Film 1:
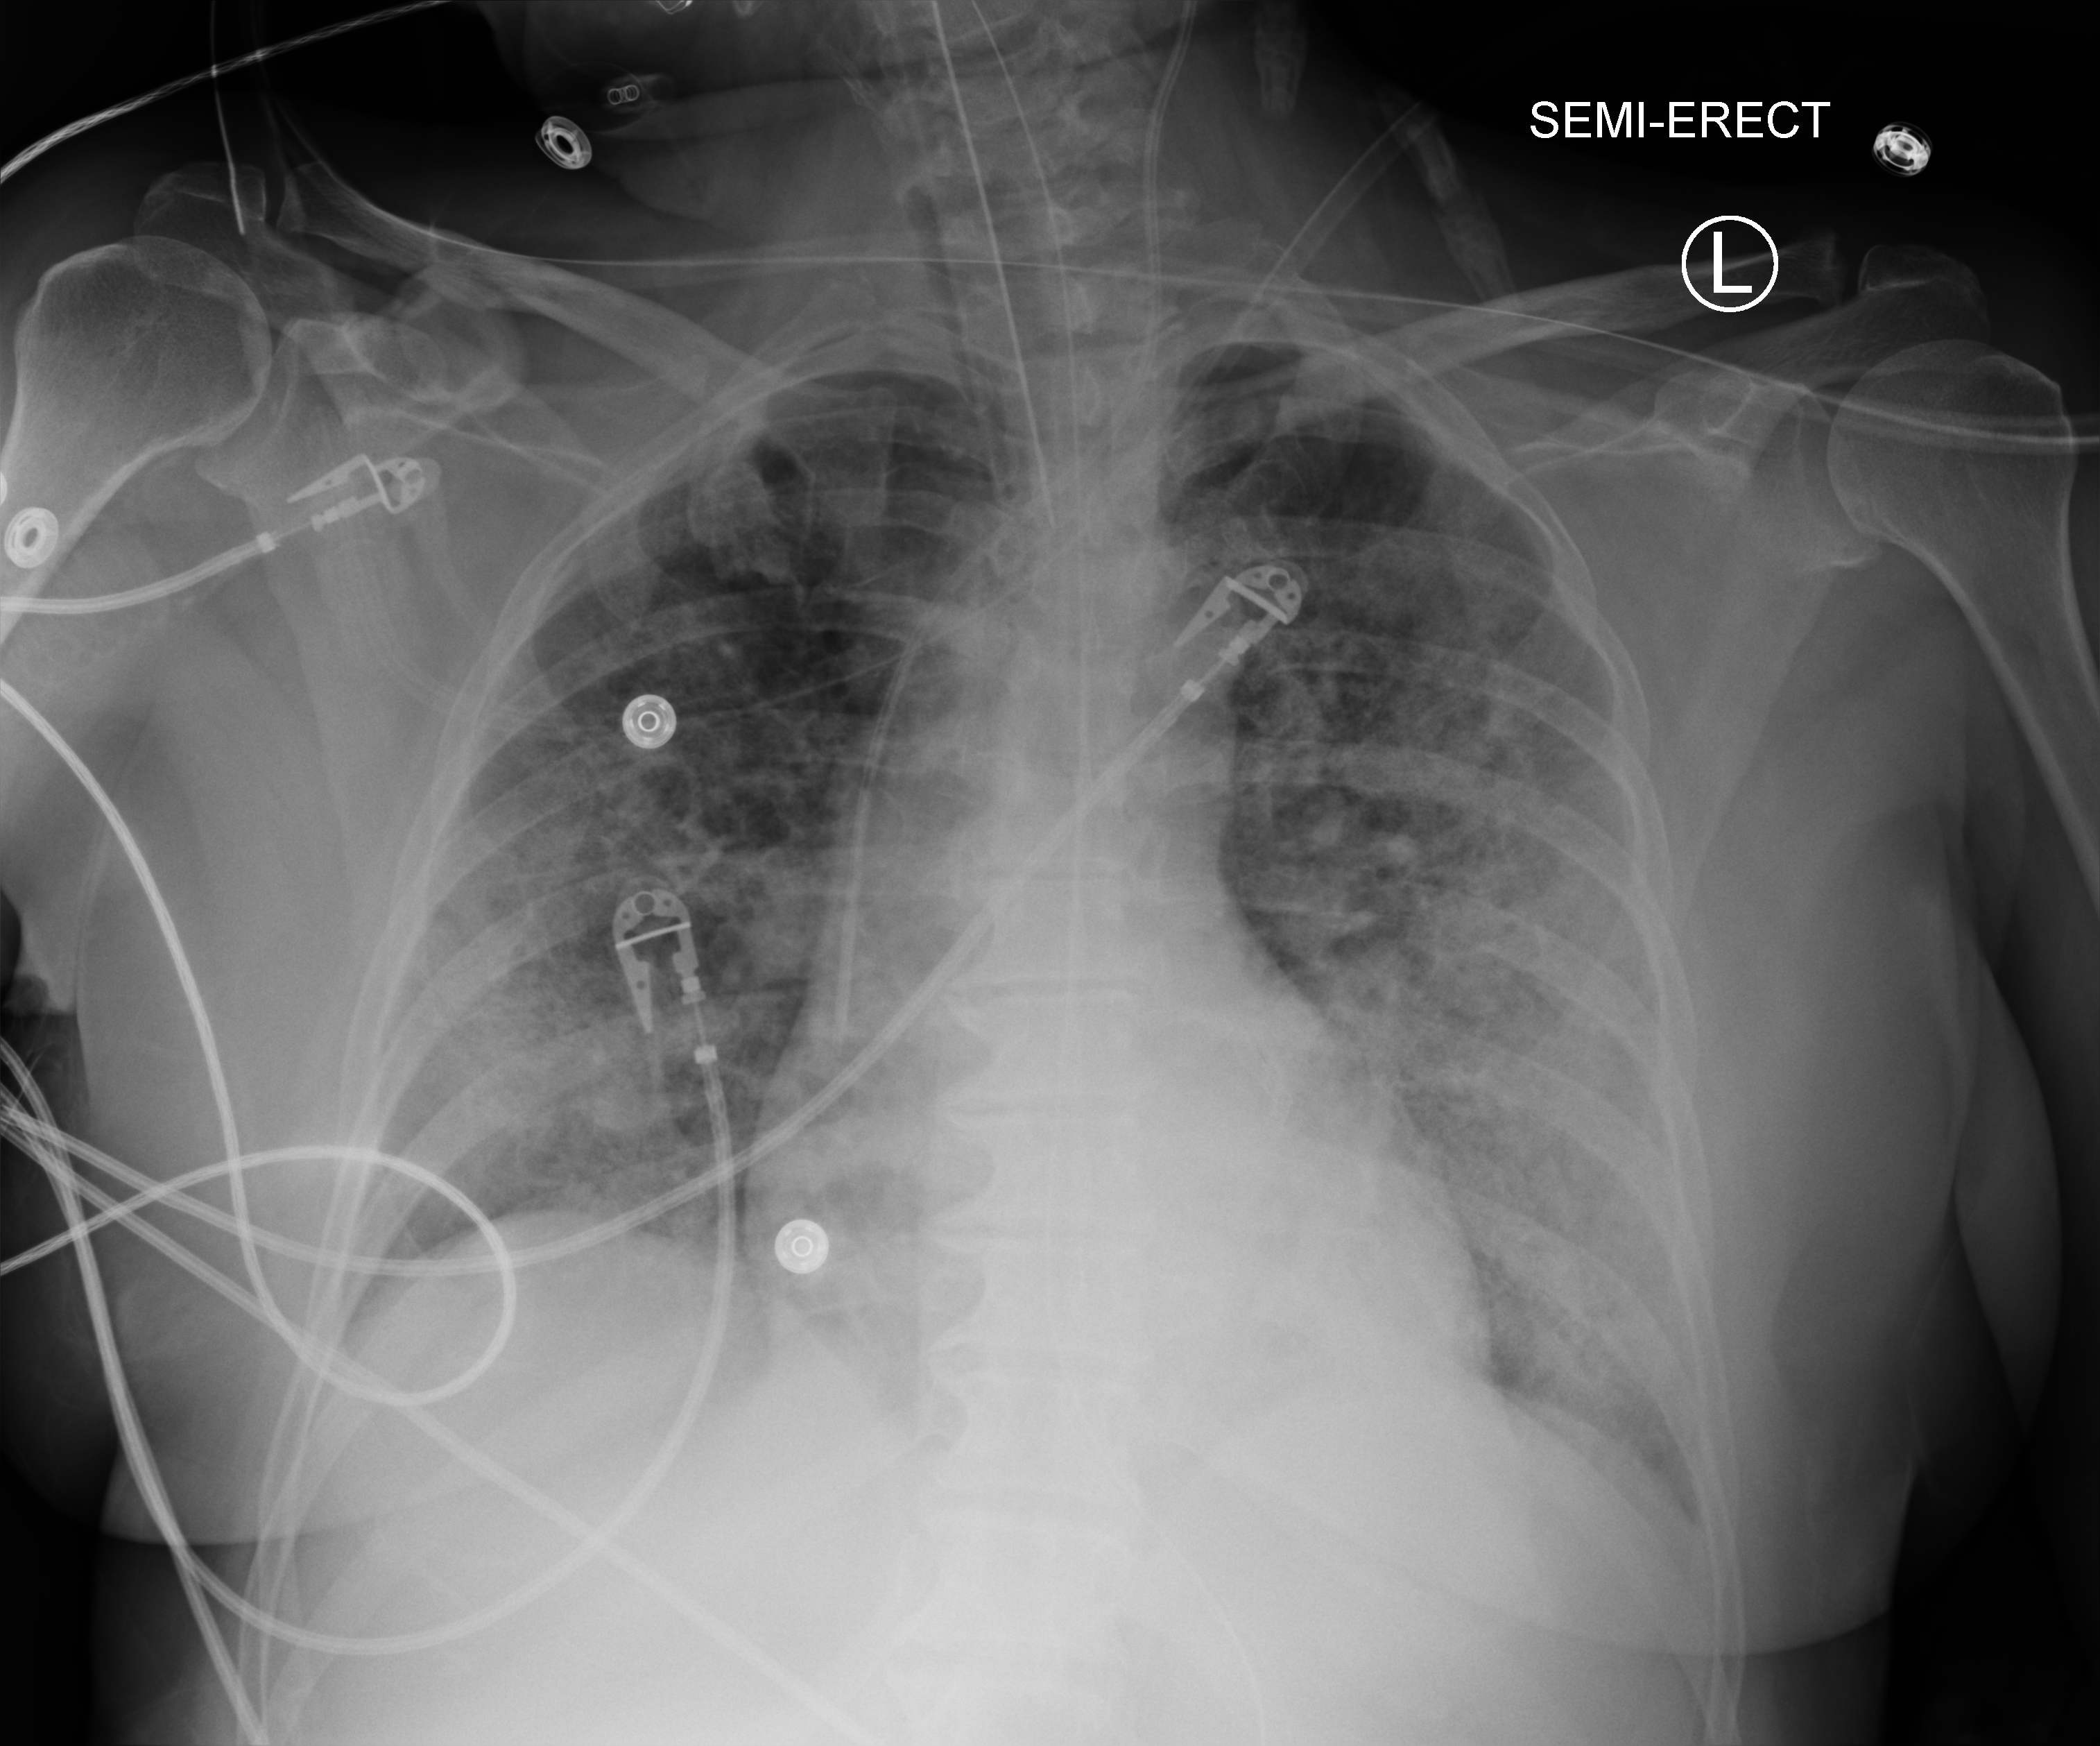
Frontal chest film.
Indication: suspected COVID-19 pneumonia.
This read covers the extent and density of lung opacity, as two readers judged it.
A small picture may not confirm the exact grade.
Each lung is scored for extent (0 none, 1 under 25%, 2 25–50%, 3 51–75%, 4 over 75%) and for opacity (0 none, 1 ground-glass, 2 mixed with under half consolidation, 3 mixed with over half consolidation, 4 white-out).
Reader 1: extent right 3, left 3 (total 6); opacity right 1, left 1 (total 2).
Reader 2: extent right 3, left 3 (total 6); opacity right 1, left 1 (total 2).
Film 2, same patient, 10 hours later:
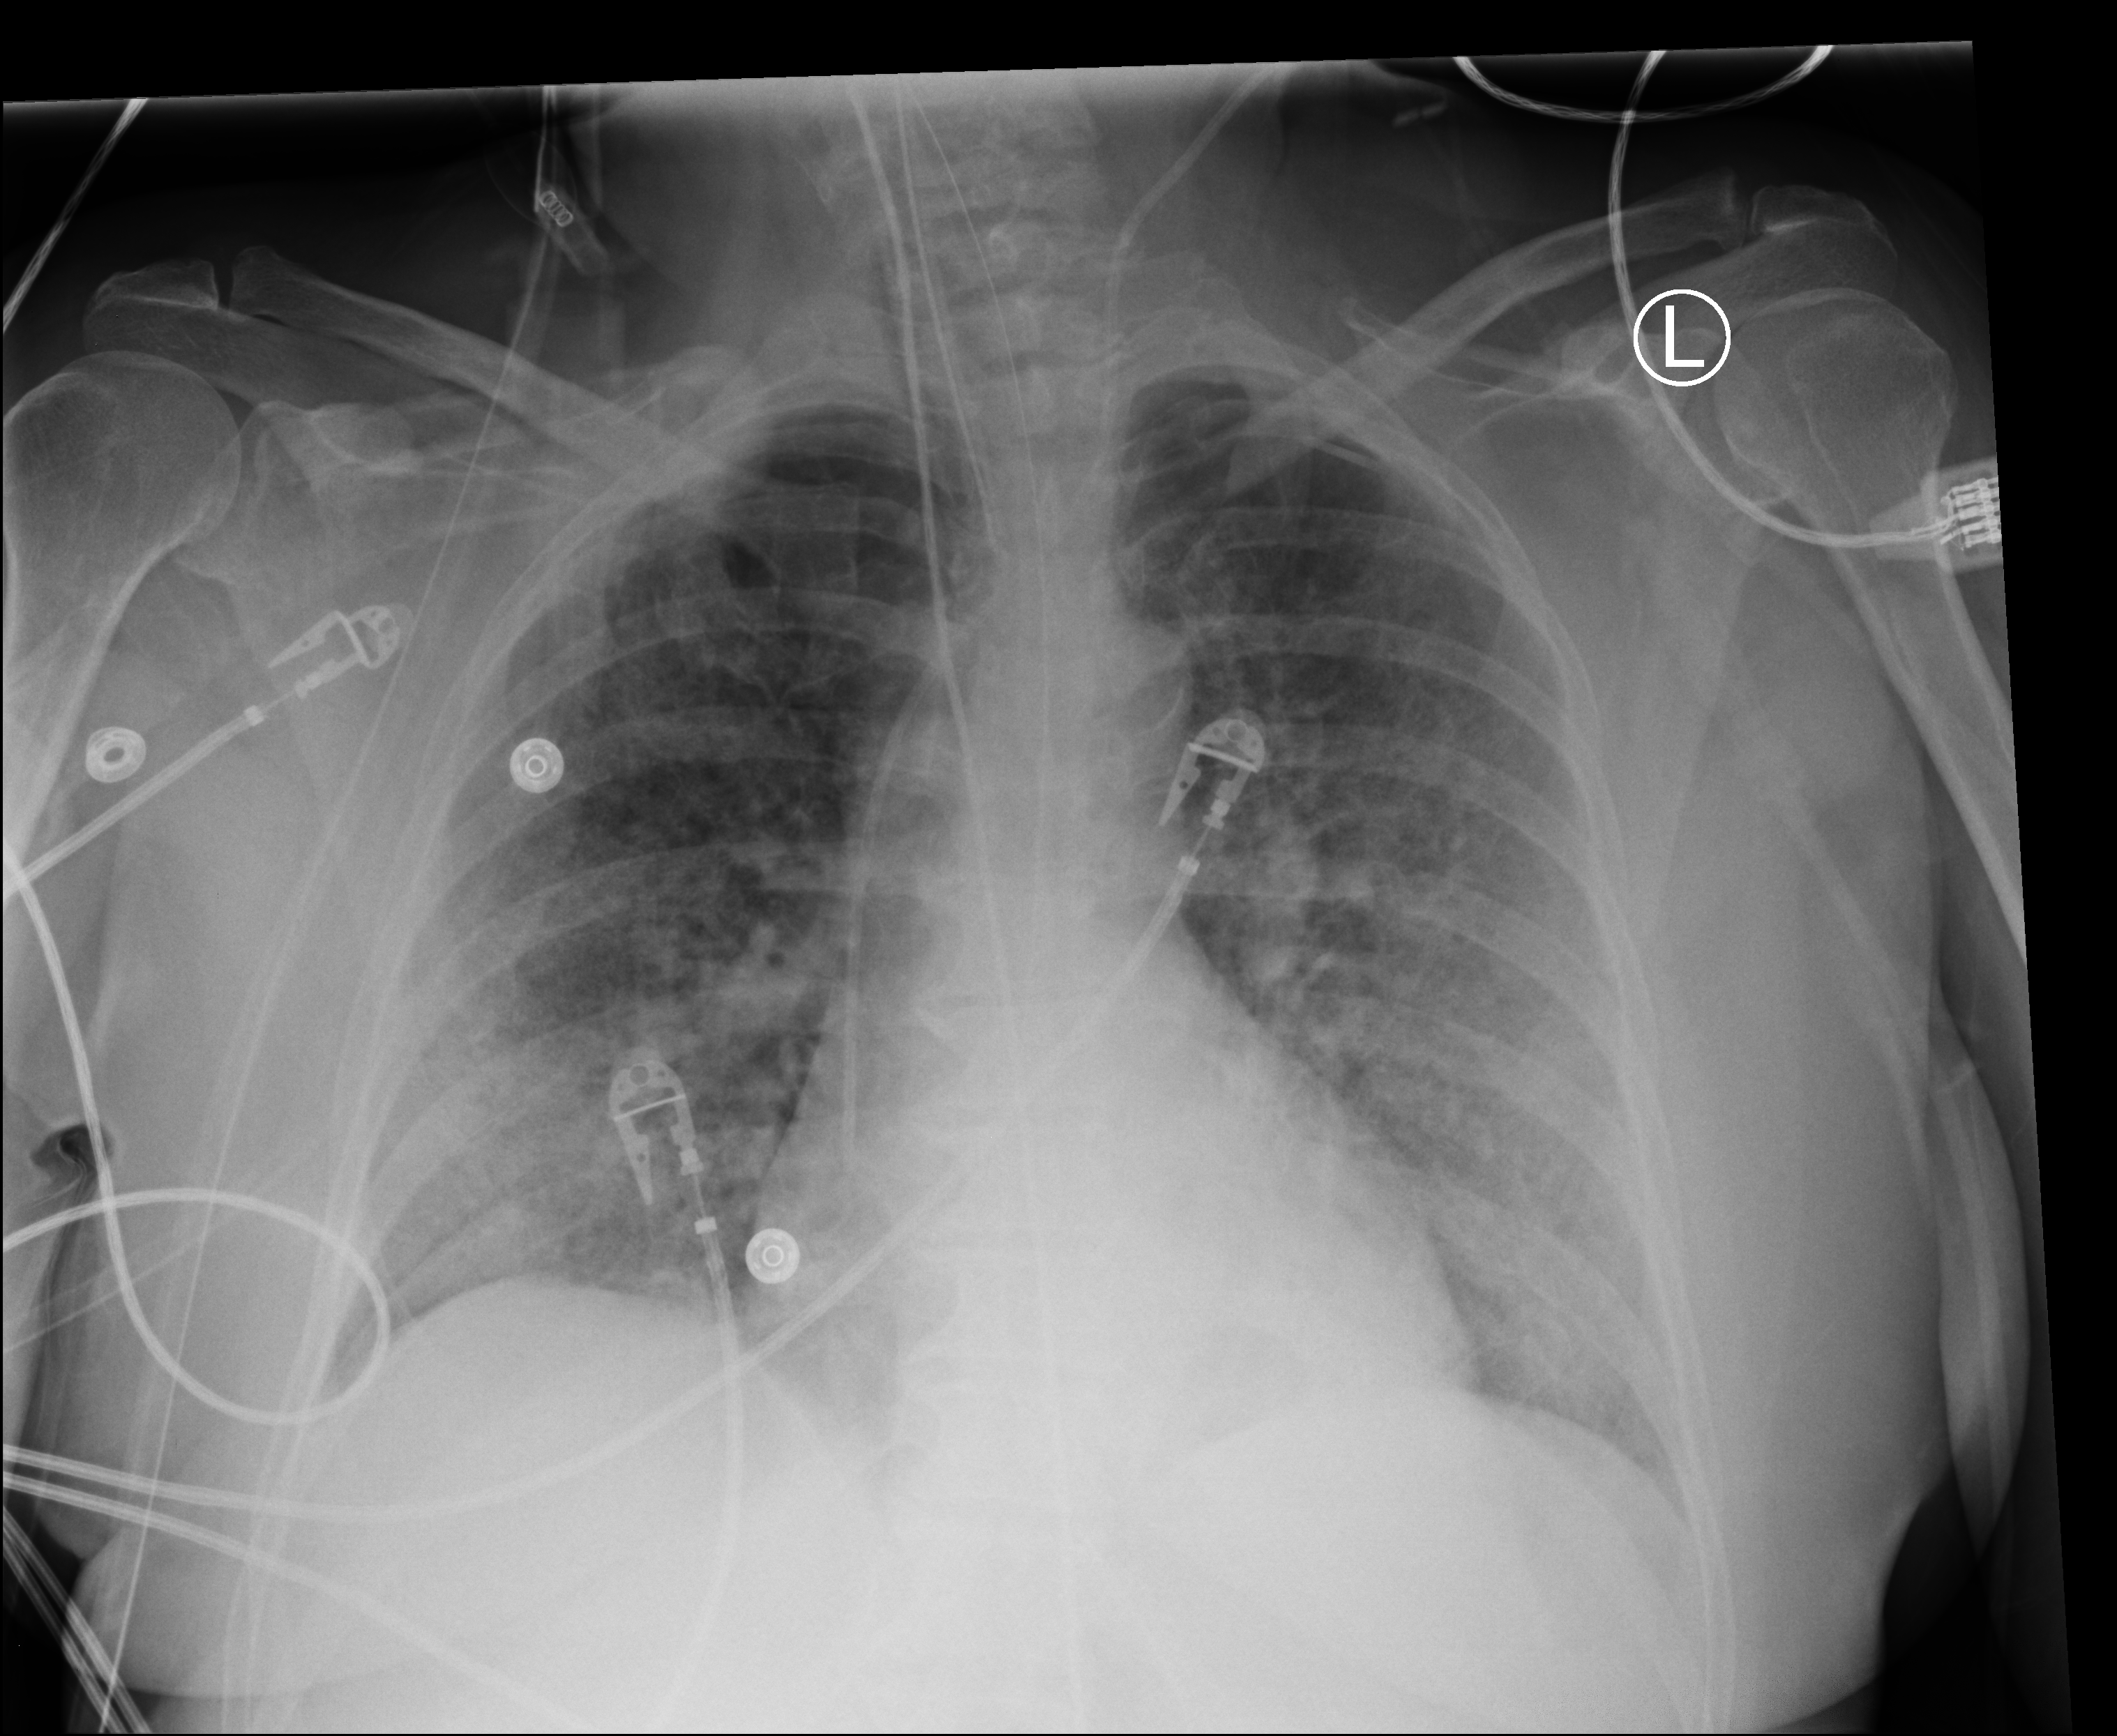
Reader 1: extent right 3, left 3 (total 6); opacity right 1, left 1 (total 2).
Reader 2: extent right 2, left 3 (total 5); opacity right 1, left 1 (total 2).
Mean total extent fell from 6 of 8 on the first film to 5.5 on the last.